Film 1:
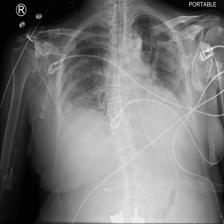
Frontal chest radiograph.
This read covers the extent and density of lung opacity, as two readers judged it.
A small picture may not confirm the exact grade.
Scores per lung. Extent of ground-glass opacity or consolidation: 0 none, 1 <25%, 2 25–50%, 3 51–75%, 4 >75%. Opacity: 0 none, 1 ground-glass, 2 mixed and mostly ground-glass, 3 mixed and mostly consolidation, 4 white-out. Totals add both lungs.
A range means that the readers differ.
Right lung extent 3, opacity 2; left lung extent 3, opacity 2. Mean totals: extent 6 of 8, opacity 4 of 8.
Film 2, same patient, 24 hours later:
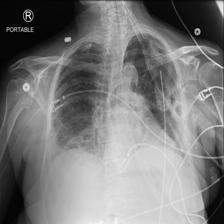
Right lung extent 2–3, opacity 2; left lung extent 2, opacity 2. Mean totals: extent 4.5 of 8, opacity 4 of 8.
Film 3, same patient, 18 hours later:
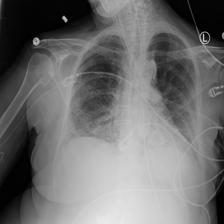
Right lung extent 2–3, opacity 2; left lung extent 2, opacity 2. Mean totals: extent 4.5 of 8, opacity 4 of 8.
From the first film to the last, mean total extent fell from 6 to 4.5 of 8.